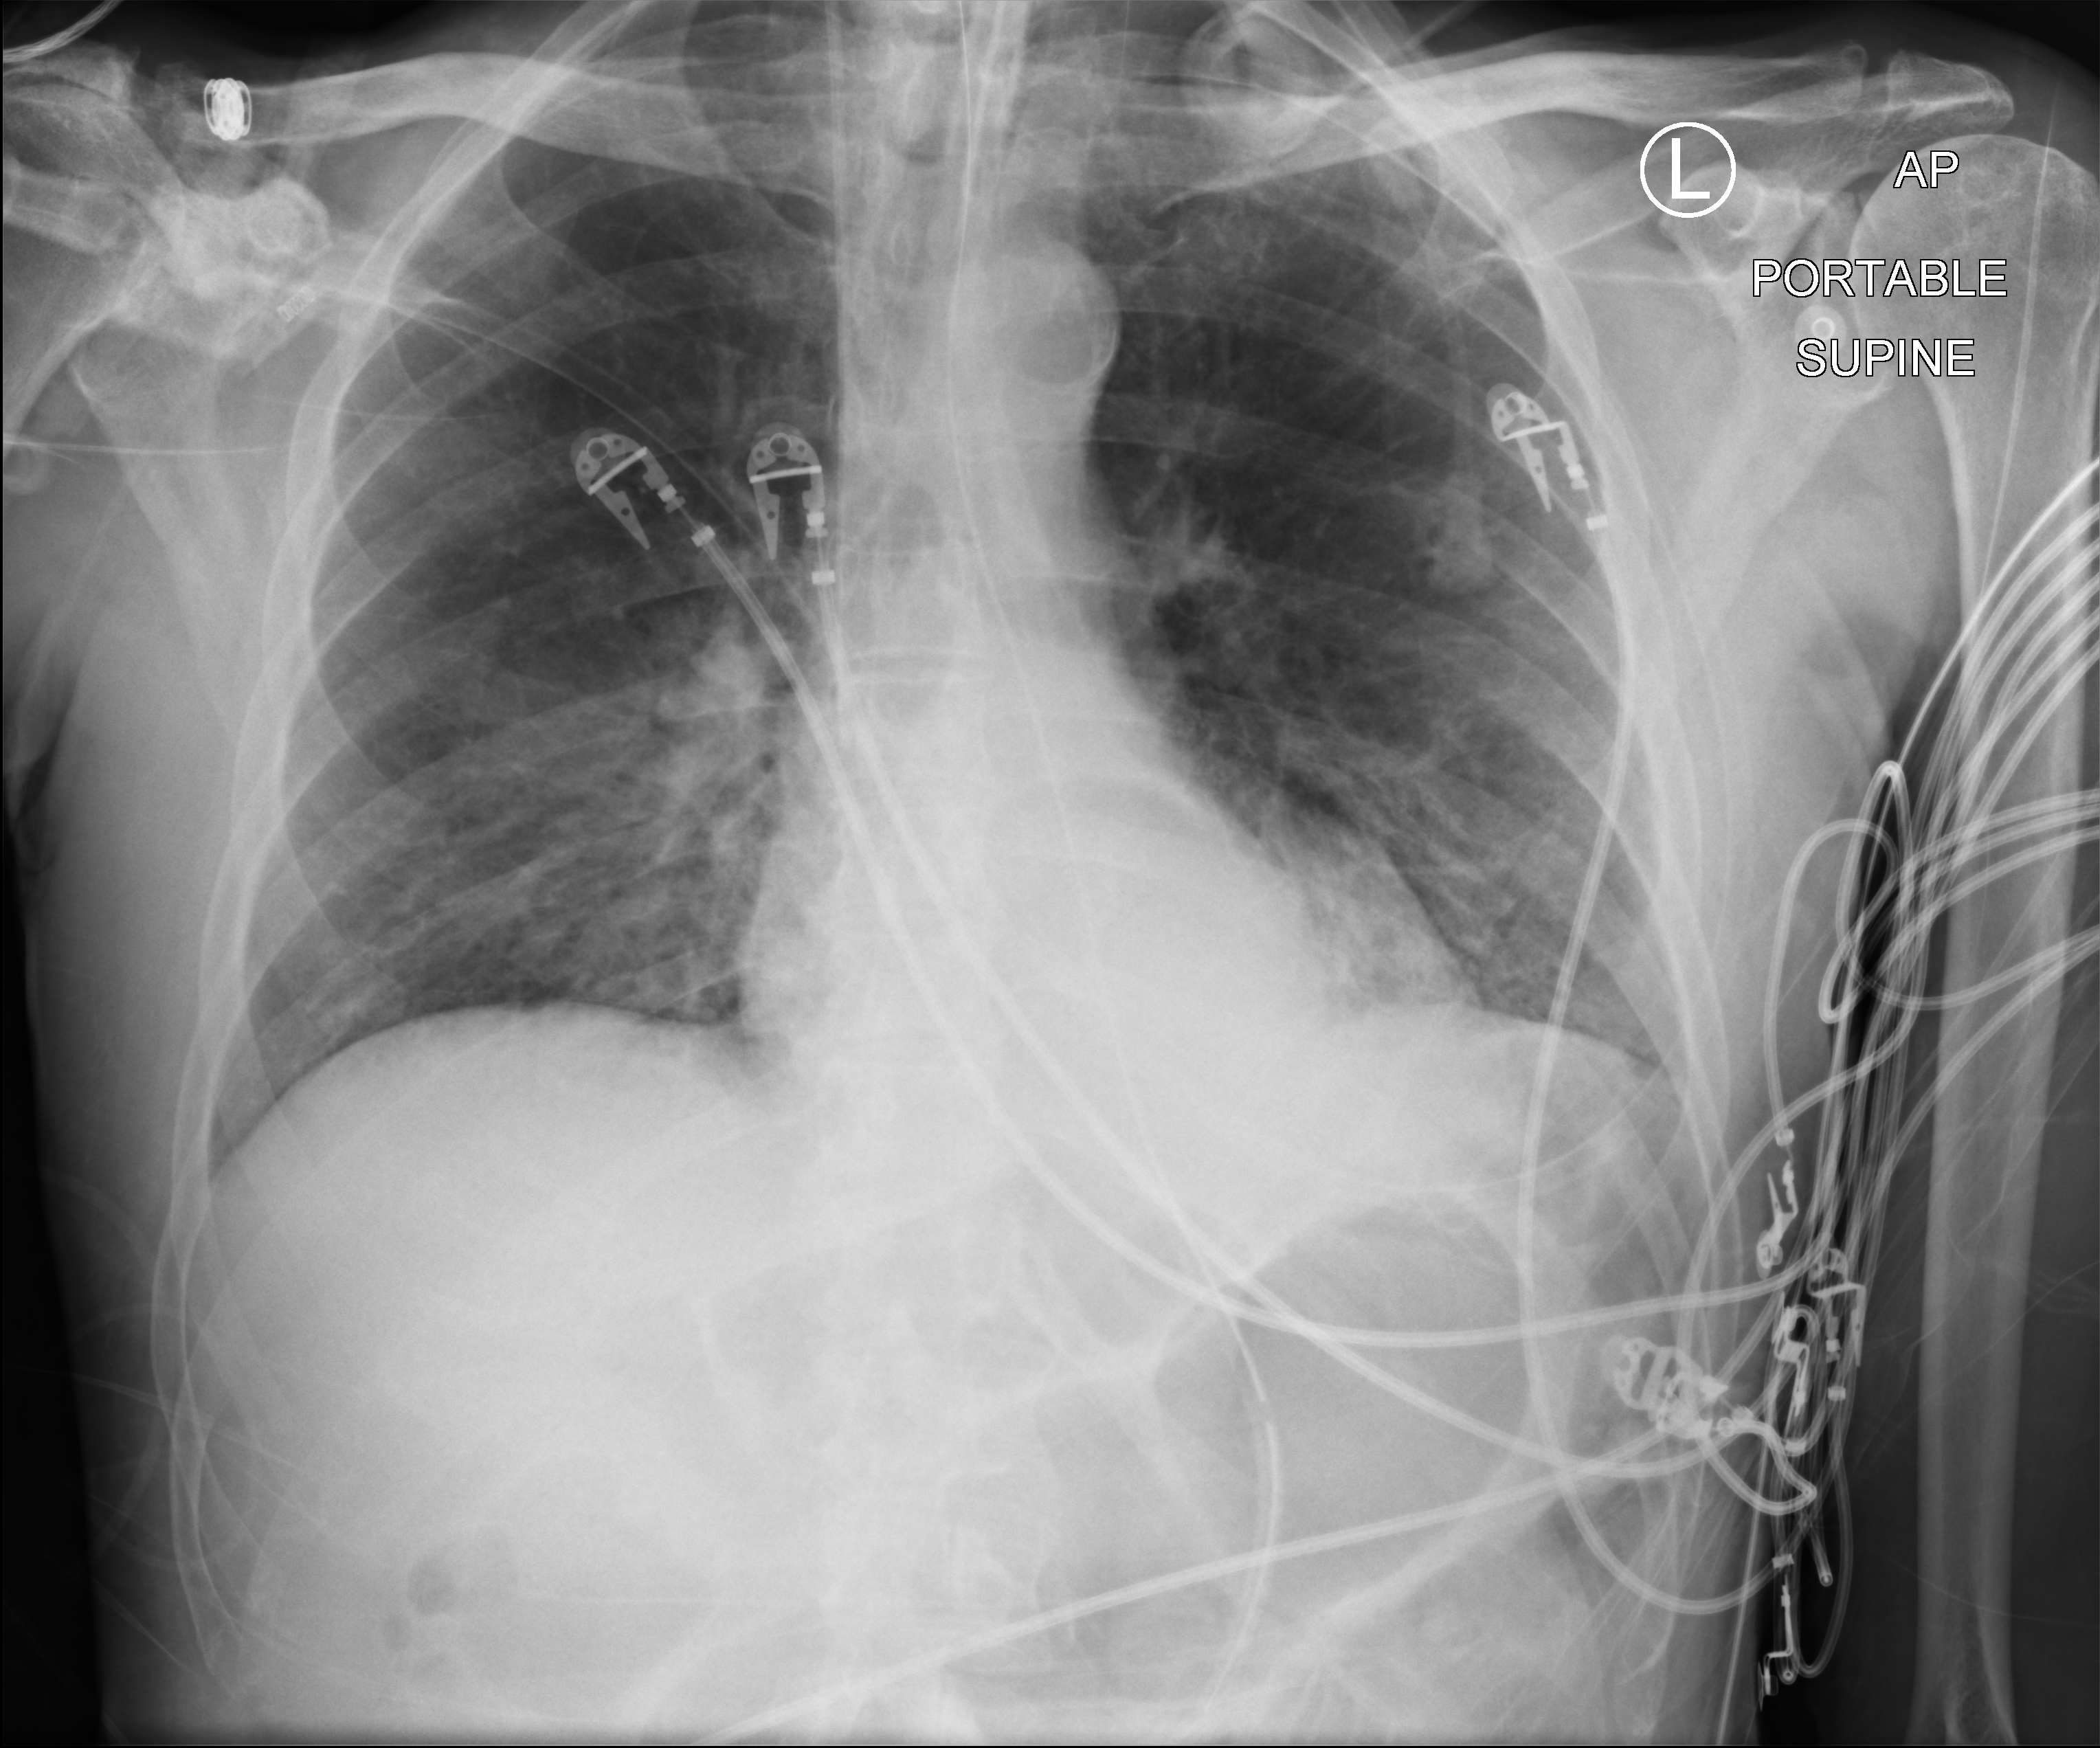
Frontal chest film.
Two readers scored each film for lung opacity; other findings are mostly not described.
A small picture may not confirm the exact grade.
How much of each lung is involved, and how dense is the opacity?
Right lung: mixed opacity, mostly ground-glass, involving 25–50%. Left lung: mixed opacity, mostly ground-glass, involving under 25%.